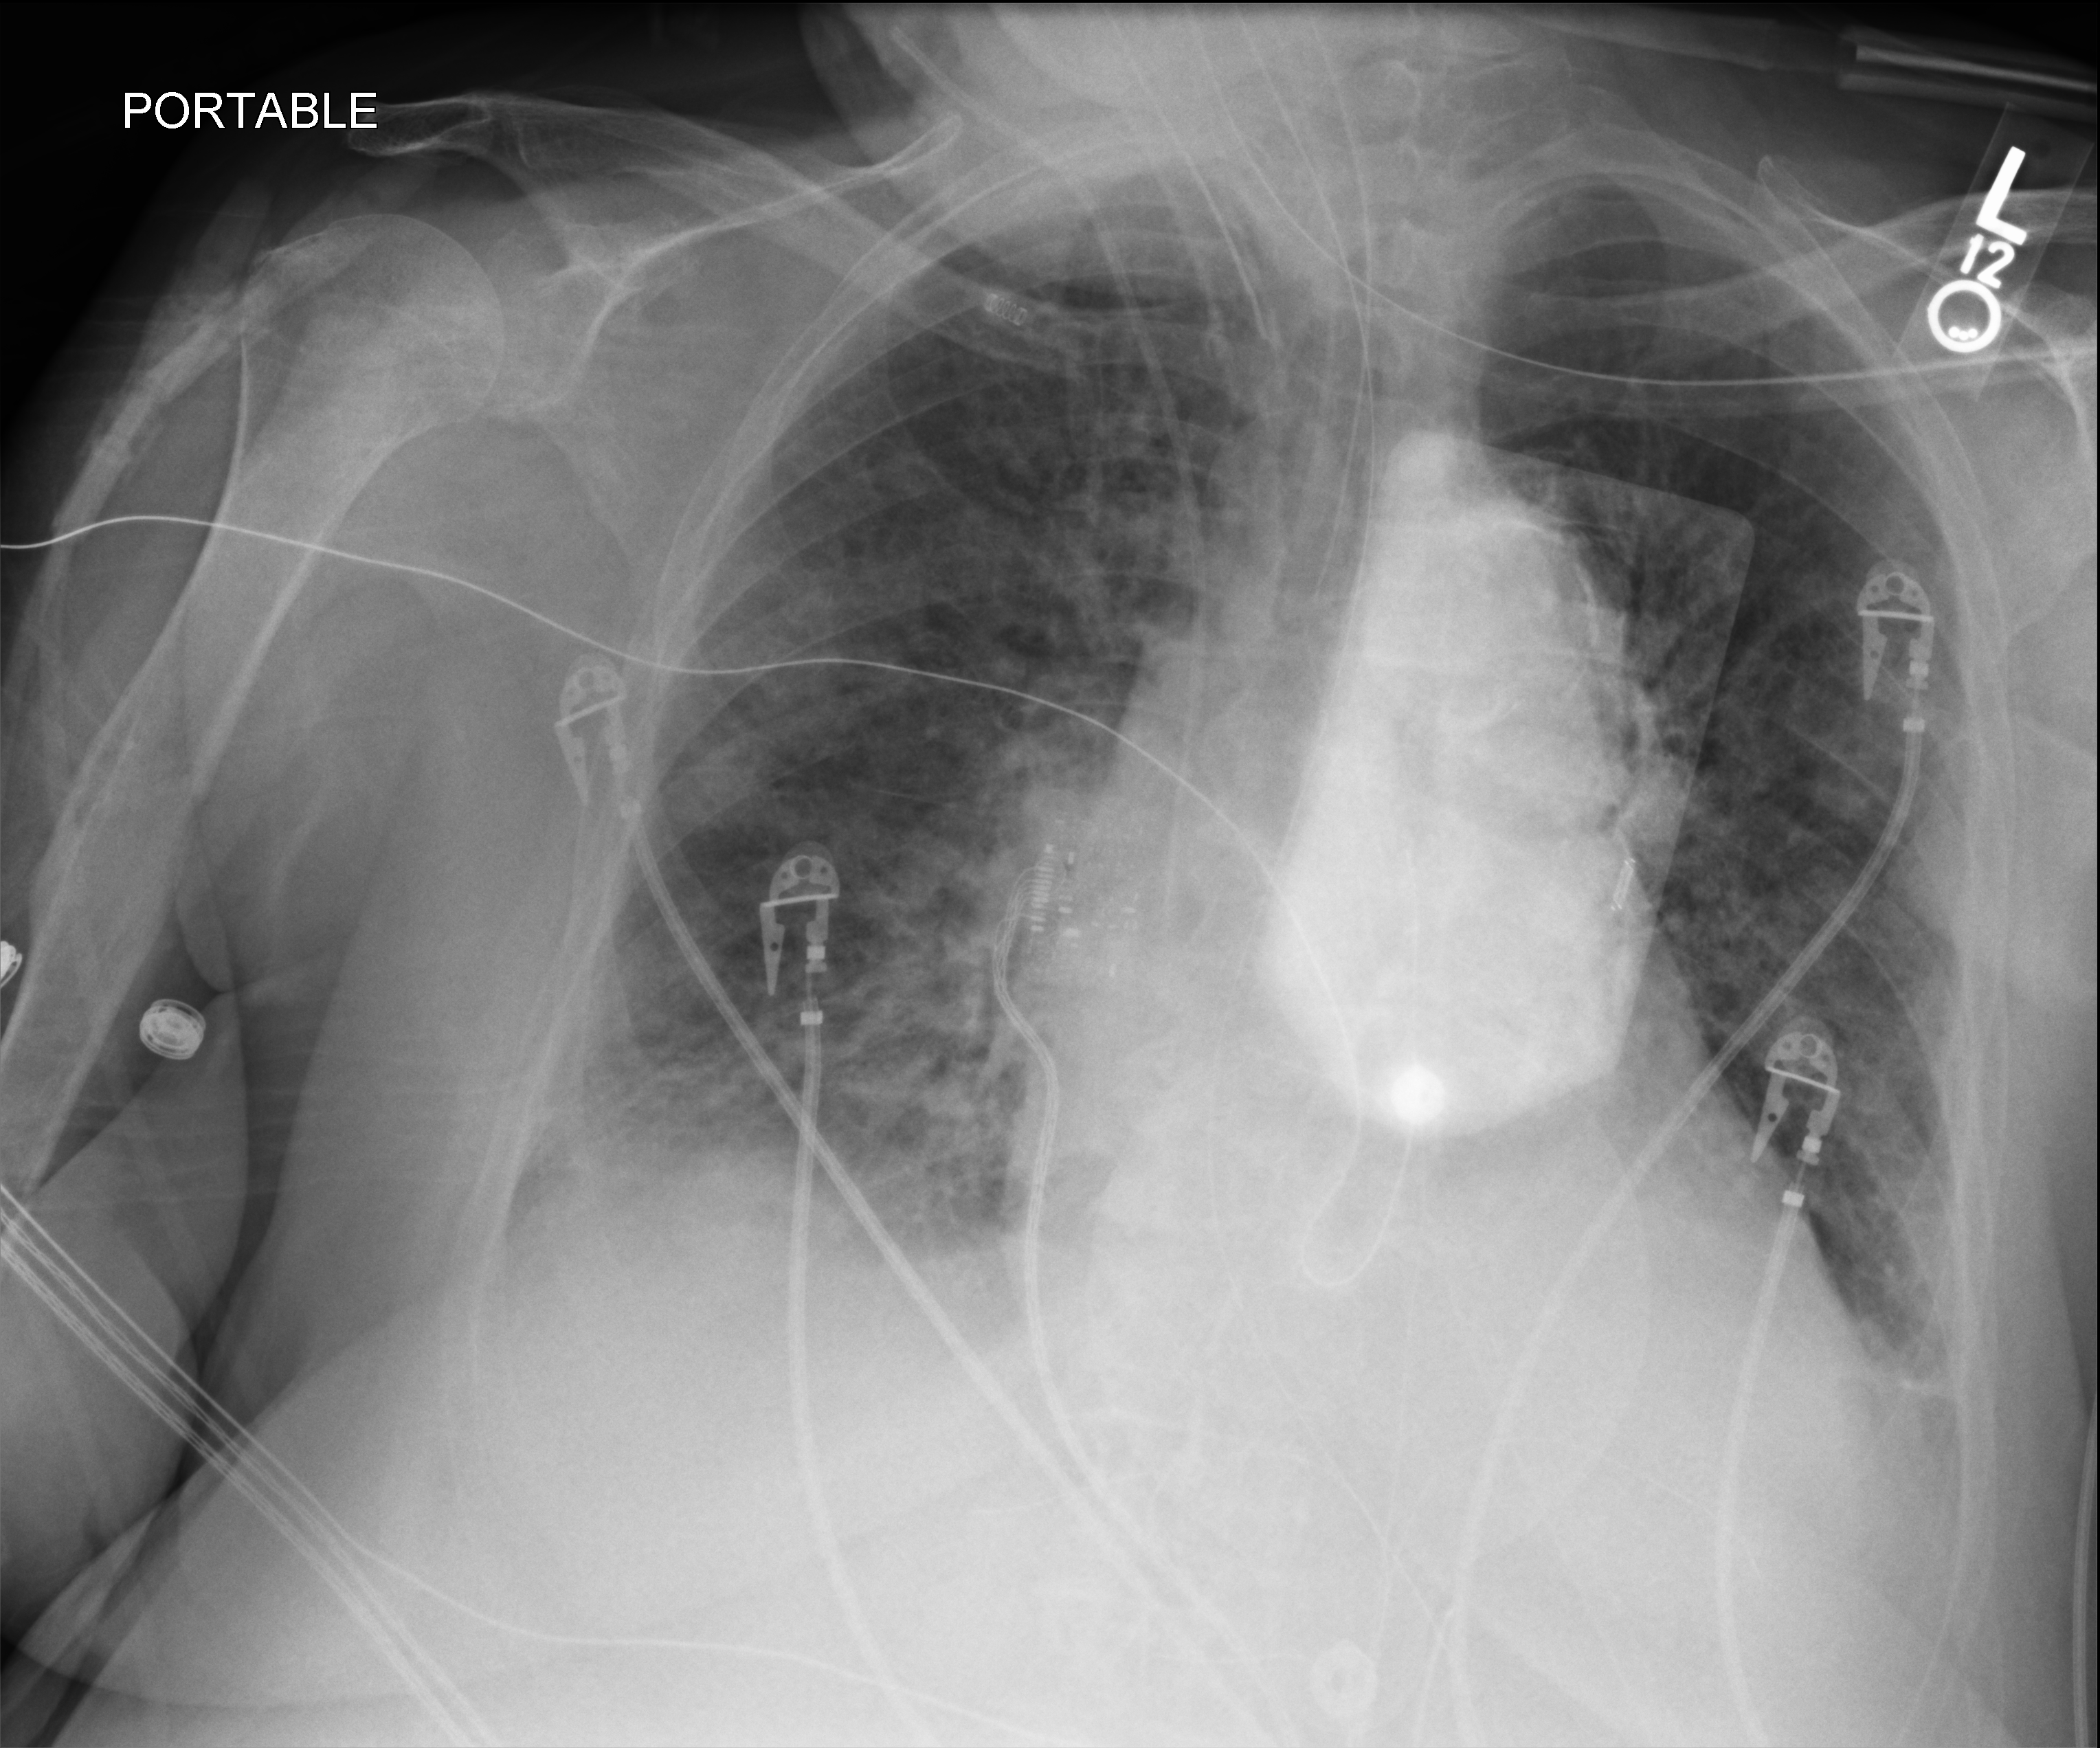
Frontal chest radiograph.
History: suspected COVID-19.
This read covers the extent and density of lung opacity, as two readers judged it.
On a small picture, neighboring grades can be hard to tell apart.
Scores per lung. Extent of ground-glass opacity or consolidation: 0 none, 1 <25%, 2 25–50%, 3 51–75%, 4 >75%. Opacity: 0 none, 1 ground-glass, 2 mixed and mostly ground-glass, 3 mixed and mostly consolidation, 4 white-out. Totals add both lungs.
Reader 1: extent right 2, left 1 (total 3); opacity right 1, left 1 (total 2).
Reader 2: extent right 2, left 1 (total 3); opacity right 1, left 1 (total 2).
Note: pacer pads limit evaluation of the left lung.